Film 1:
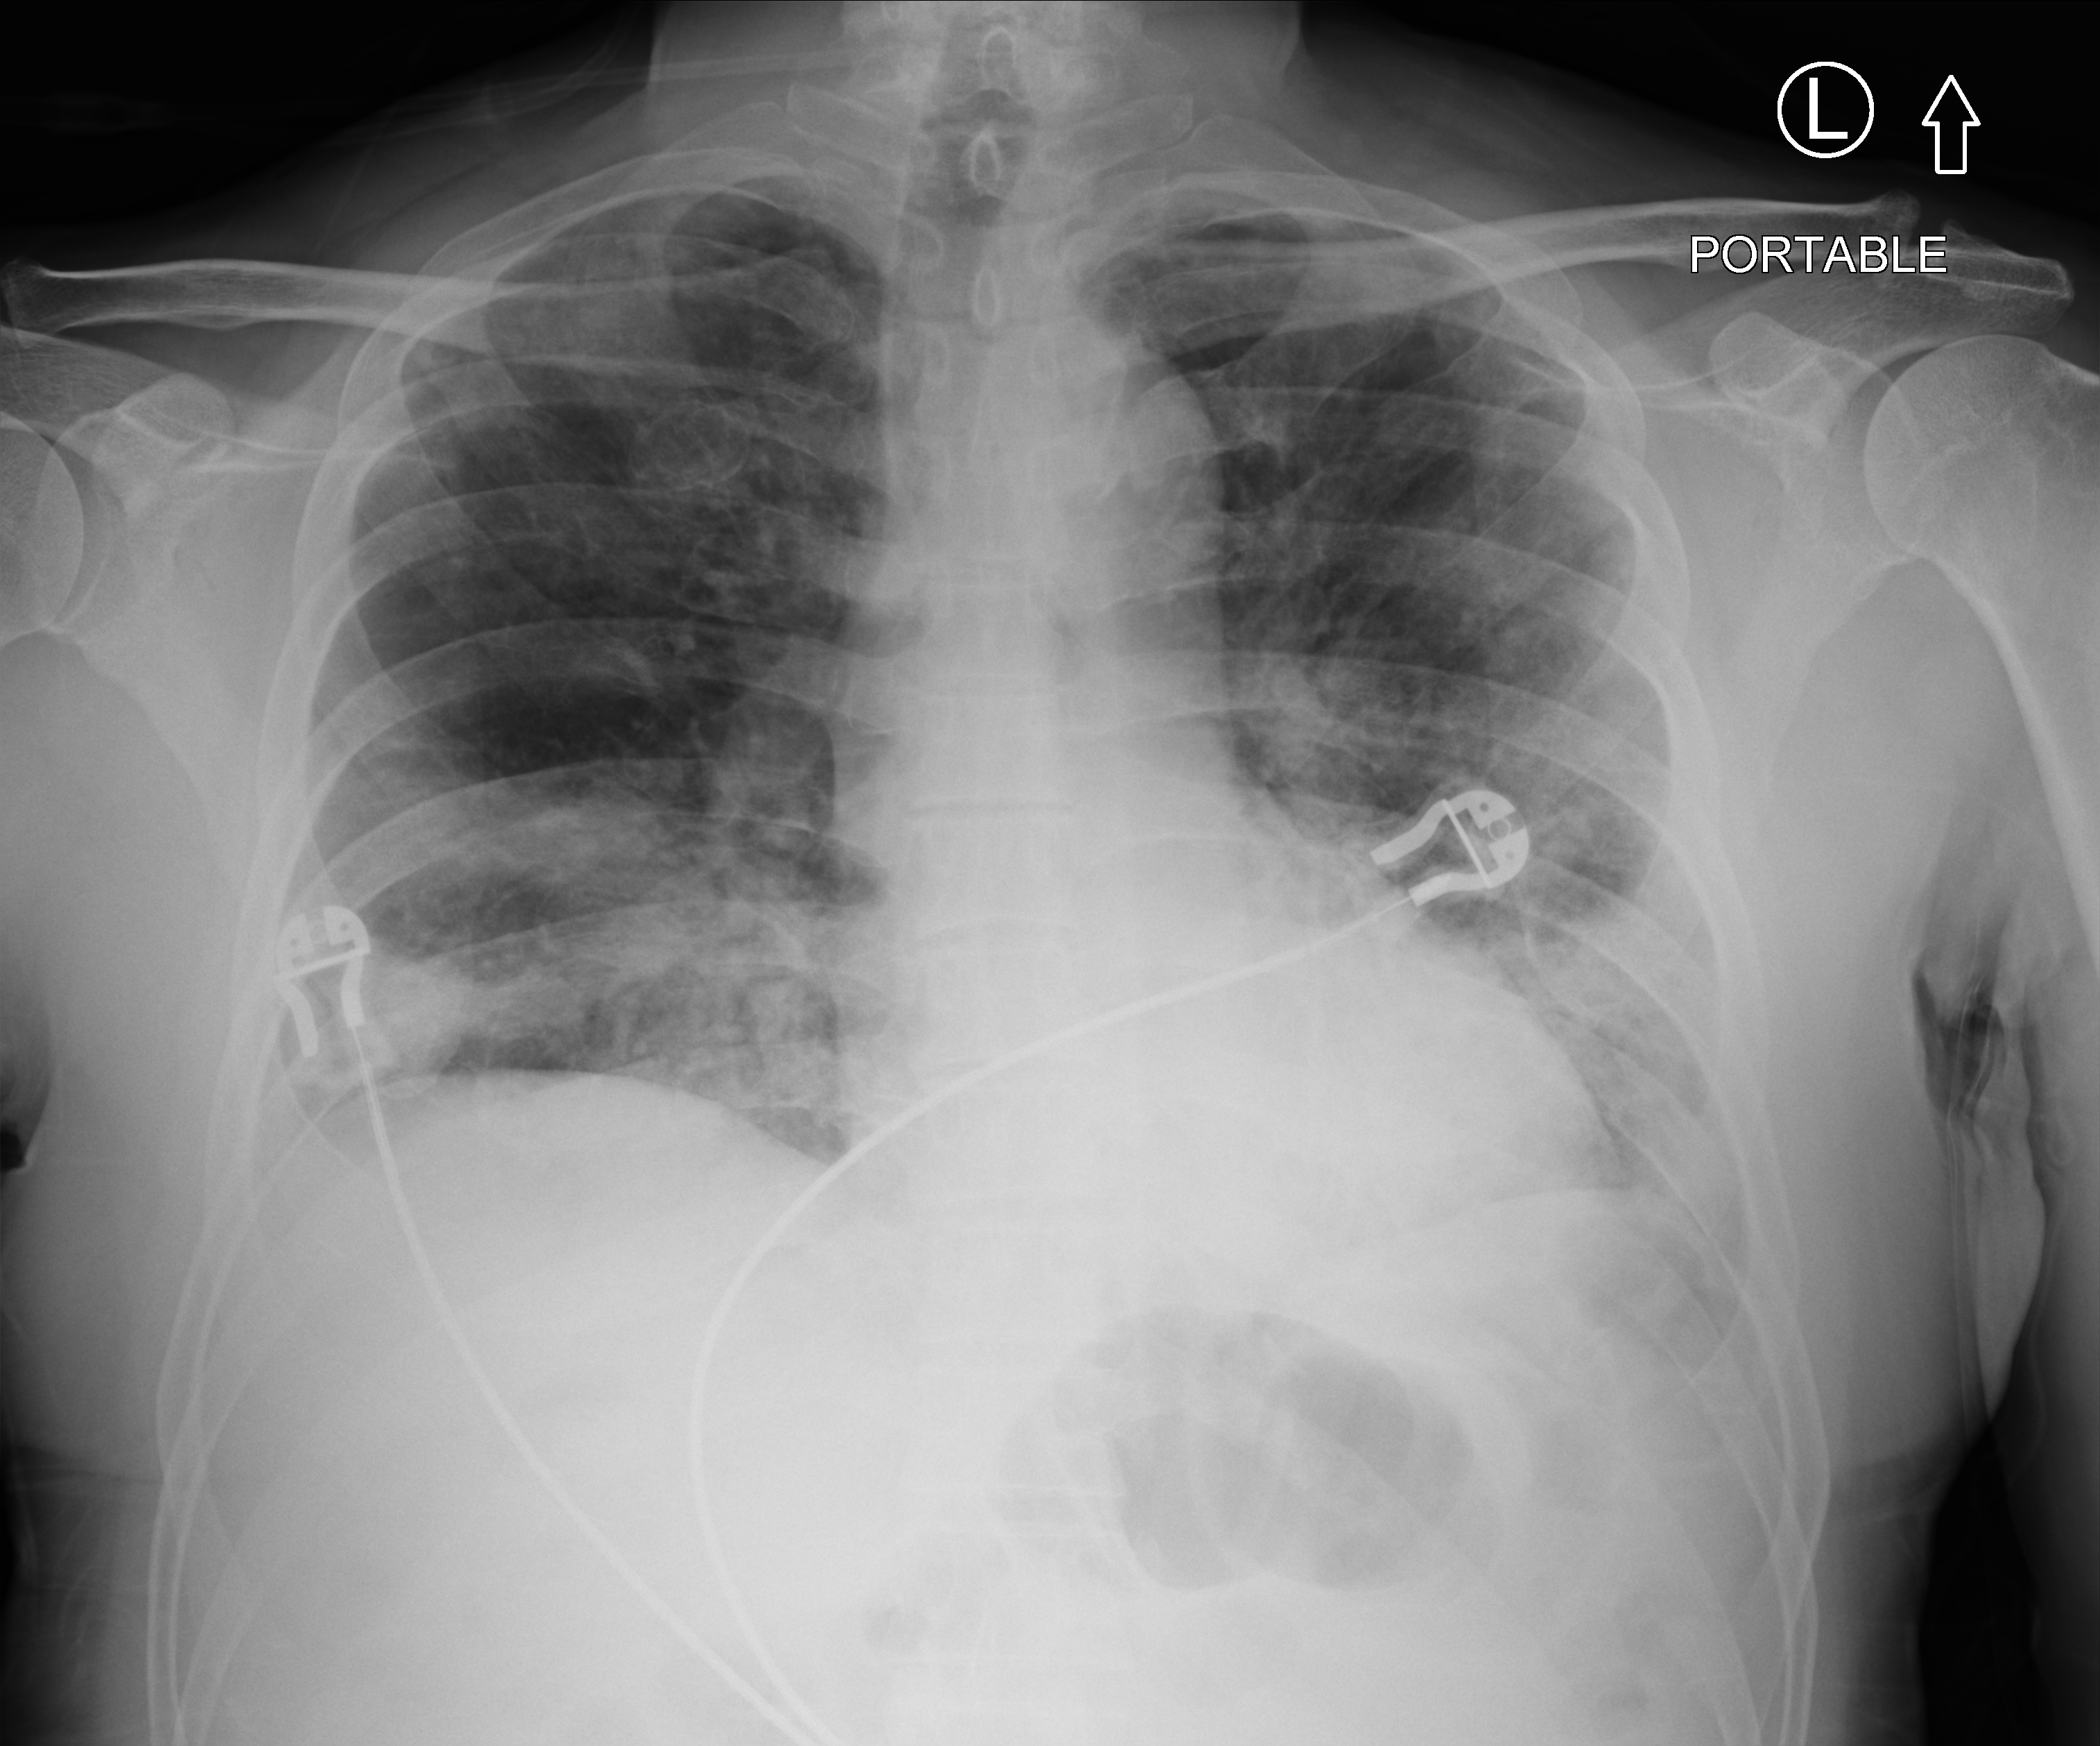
Chest X-ray, frontal view.
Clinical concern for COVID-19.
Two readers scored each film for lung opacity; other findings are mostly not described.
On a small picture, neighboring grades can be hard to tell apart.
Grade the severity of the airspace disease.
Right lung: mixed opacity, mostly ground-glass, involving 25–50%. Left lung: one reader saw mixed opacity, mostly ground-glass, involving 25–50%; the other saw mixed opacity, mostly ground-glass, involving over 75%.
Note: limited view of the left lung.
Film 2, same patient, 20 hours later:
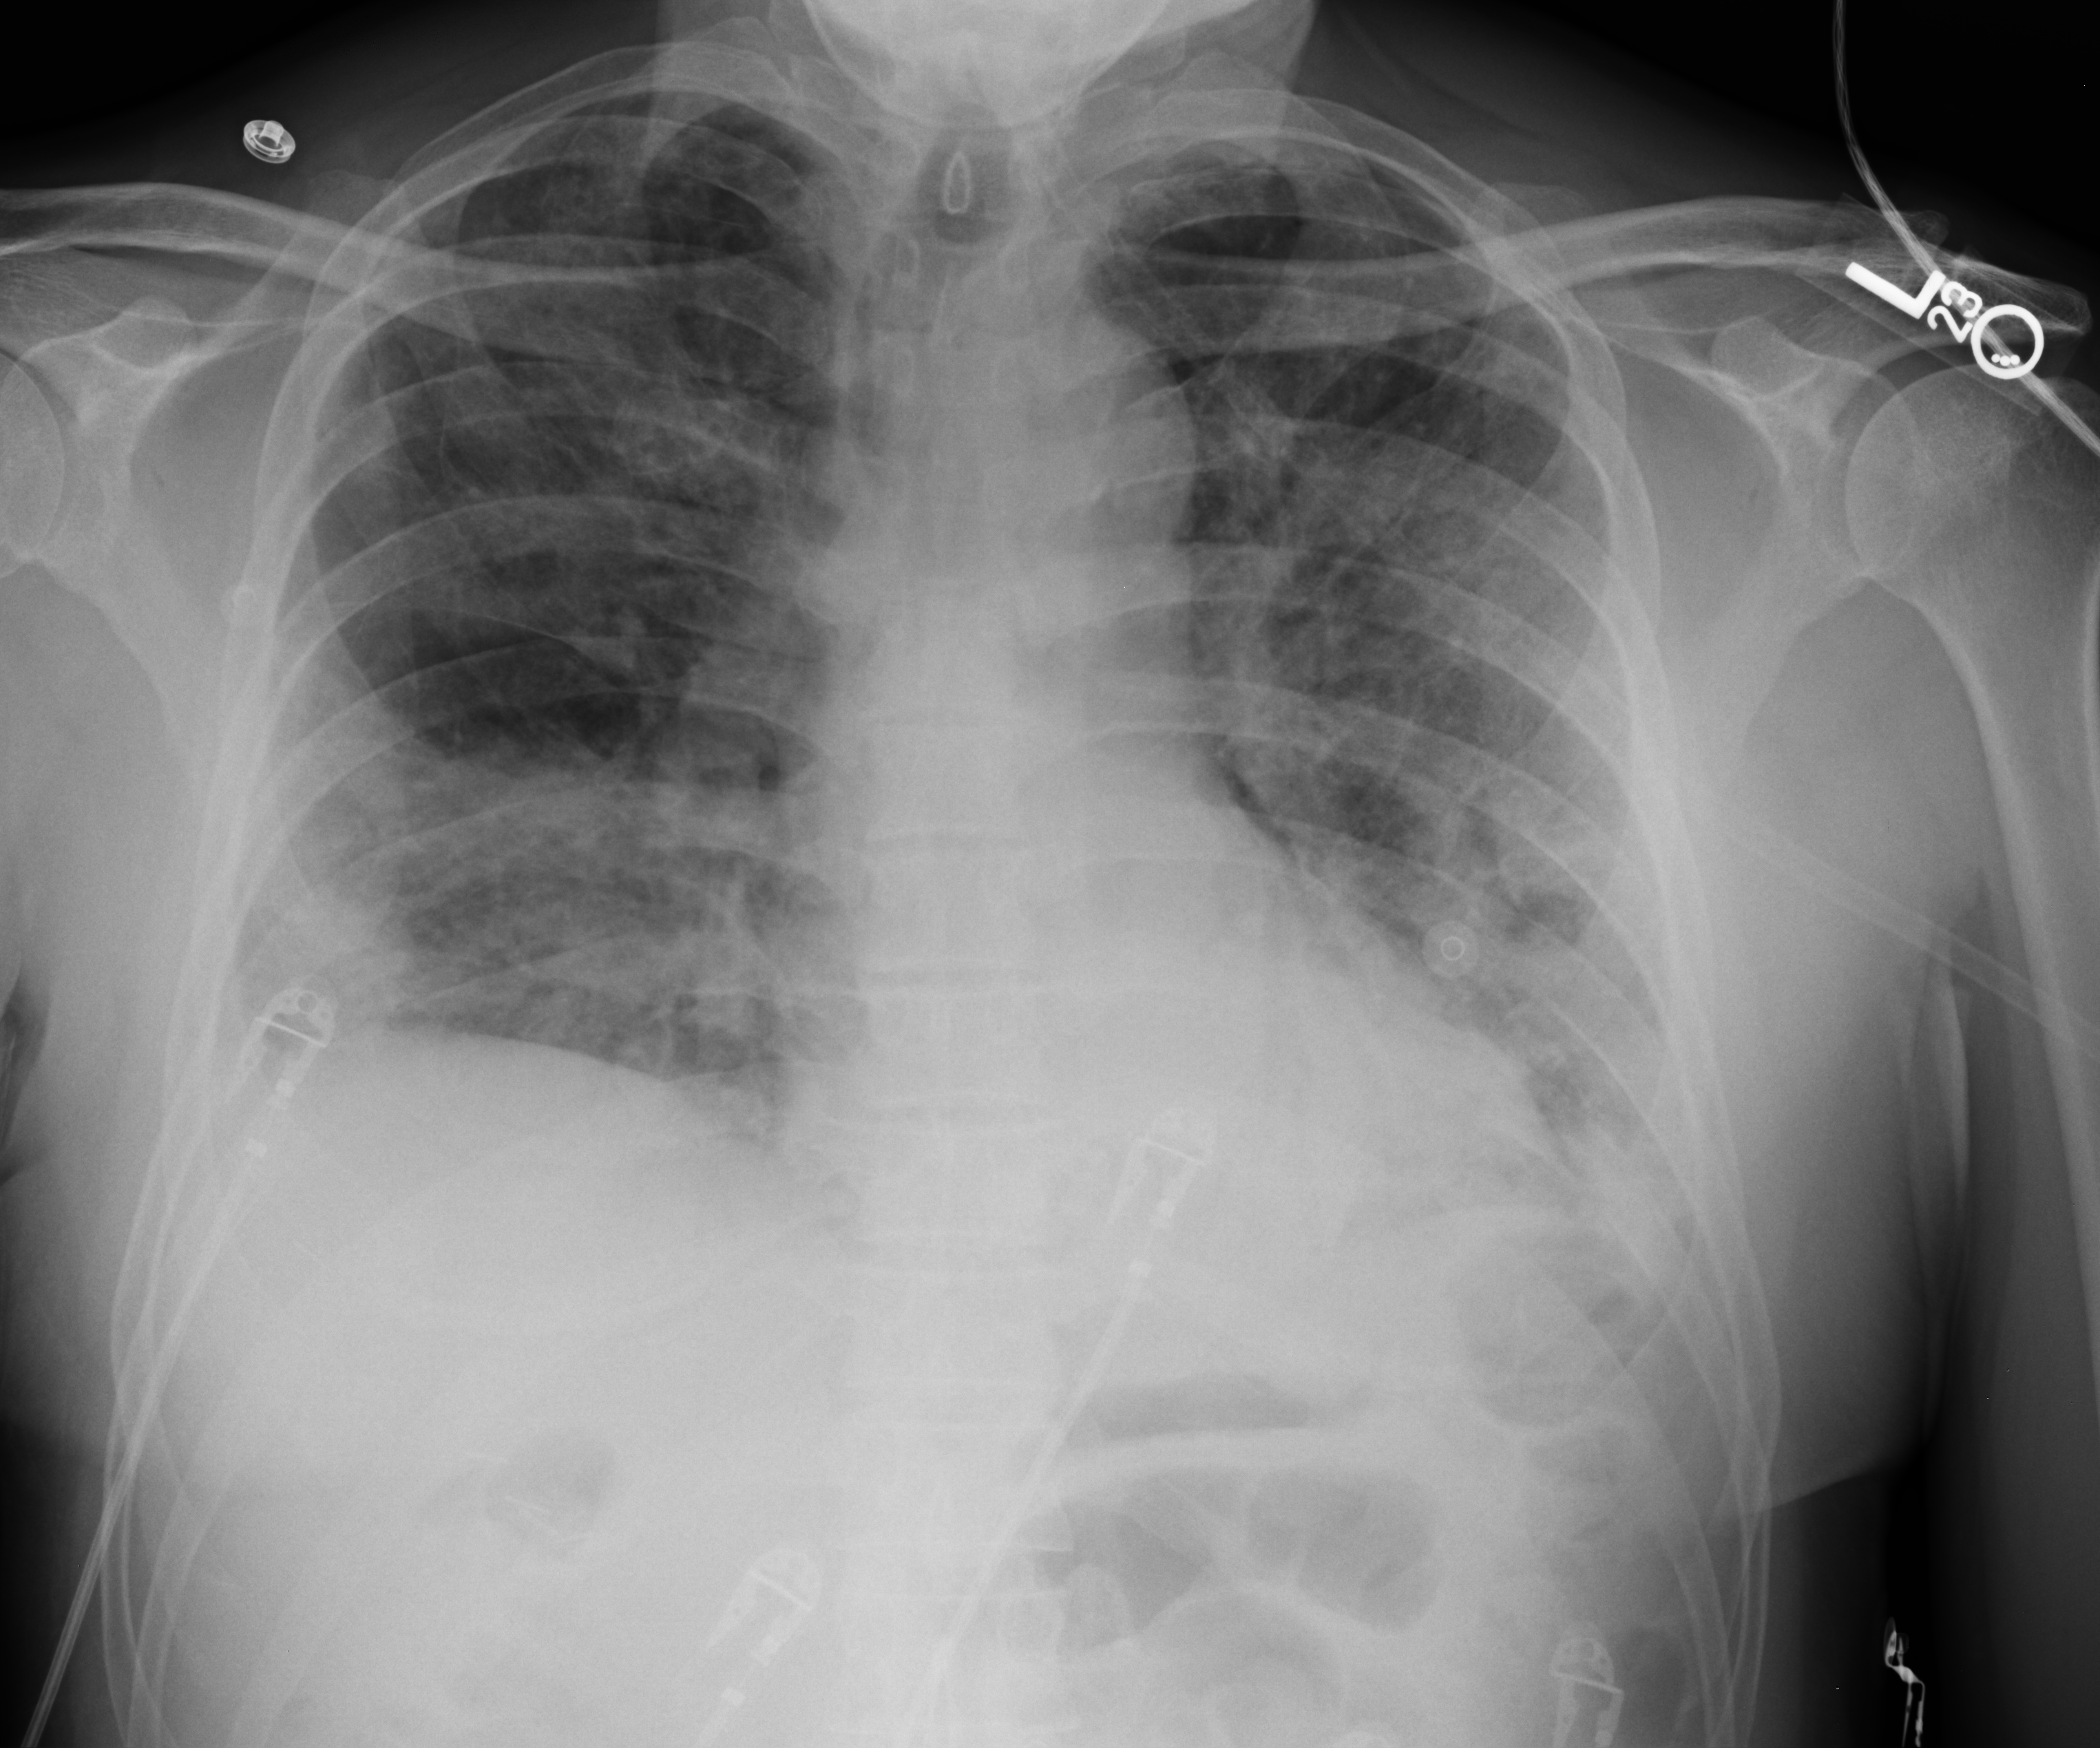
Right lung: one reader saw ground-glass opacity, involving 51–75%; the other saw mixed opacity, mostly ground-glass, involving over 75%. Left lung: one reader saw ground-glass opacity, involving 51–75%; the other saw mixed opacity, mostly ground-glass, involving over 75%.
Note: limited view of the left lung.
From the first film to the last, mean total extent rose from 5 to 7 of 8.